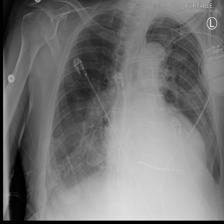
Chest X-ray, frontal view.
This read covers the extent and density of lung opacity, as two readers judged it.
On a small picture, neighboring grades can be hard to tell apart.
Right lung: ground-glass opacity, involving 25–50%. Left lung: ground-glass opacity, involving 25–75% (readers differ).